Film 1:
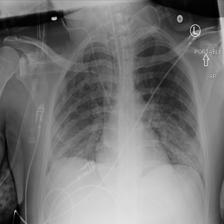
Frontal chest film.
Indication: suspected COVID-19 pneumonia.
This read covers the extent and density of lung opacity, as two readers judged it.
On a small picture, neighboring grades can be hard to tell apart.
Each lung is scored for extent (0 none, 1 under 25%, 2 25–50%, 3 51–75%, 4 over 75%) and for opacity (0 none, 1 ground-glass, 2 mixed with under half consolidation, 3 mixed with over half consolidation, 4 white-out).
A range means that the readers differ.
Right lung extent 3–4, opacity 1; left lung extent 2, opacity 1. Mean totals: extent 5.5 of 8, opacity 2 of 8.
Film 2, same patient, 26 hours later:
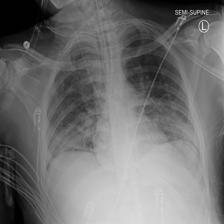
Right lung extent 2–4, opacity 1; left lung extent 2, opacity 1–3. Mean totals: extent 5 of 8, opacity 3 of 8.
Mean total extent fell from 5.5 of 8 on the first film to 5 on the last.